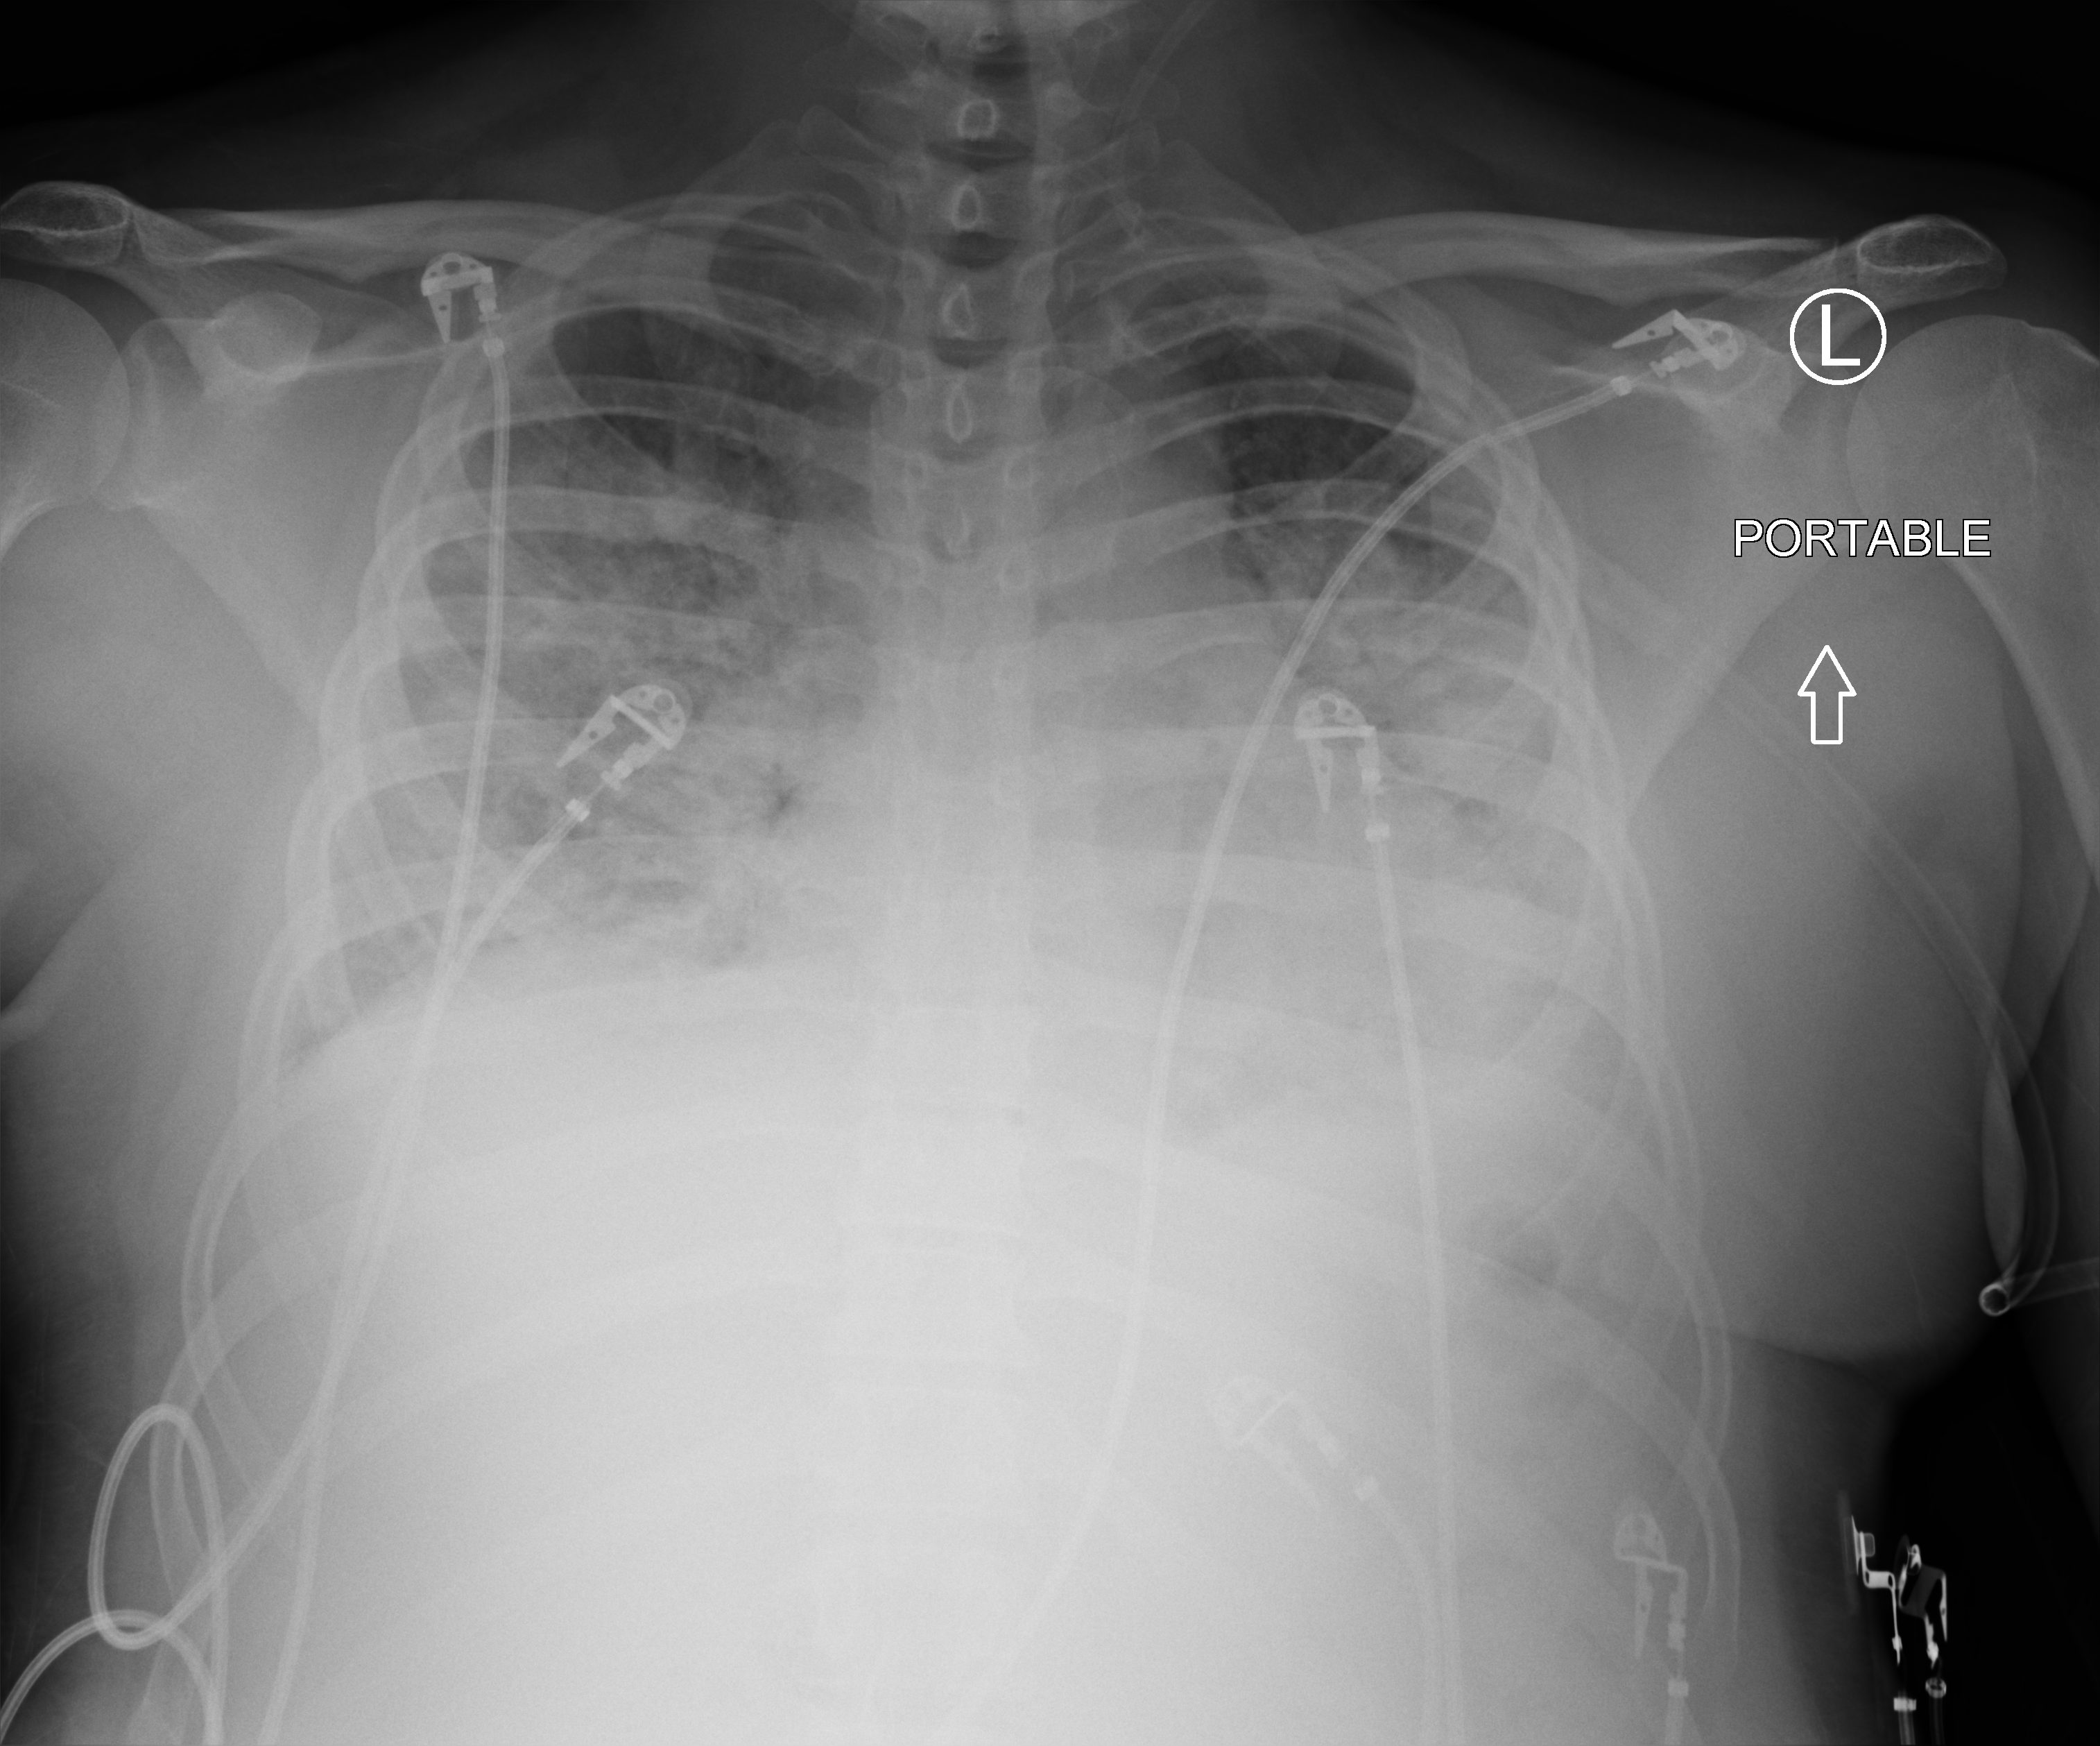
Chest X-ray, frontal view.
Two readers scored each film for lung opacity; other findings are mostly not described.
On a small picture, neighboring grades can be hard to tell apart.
Right lung: mixed opacity, mostly consolidation, involving 51–75%. Left lung: mixed opacity, mostly consolidation, involving 51–75%.